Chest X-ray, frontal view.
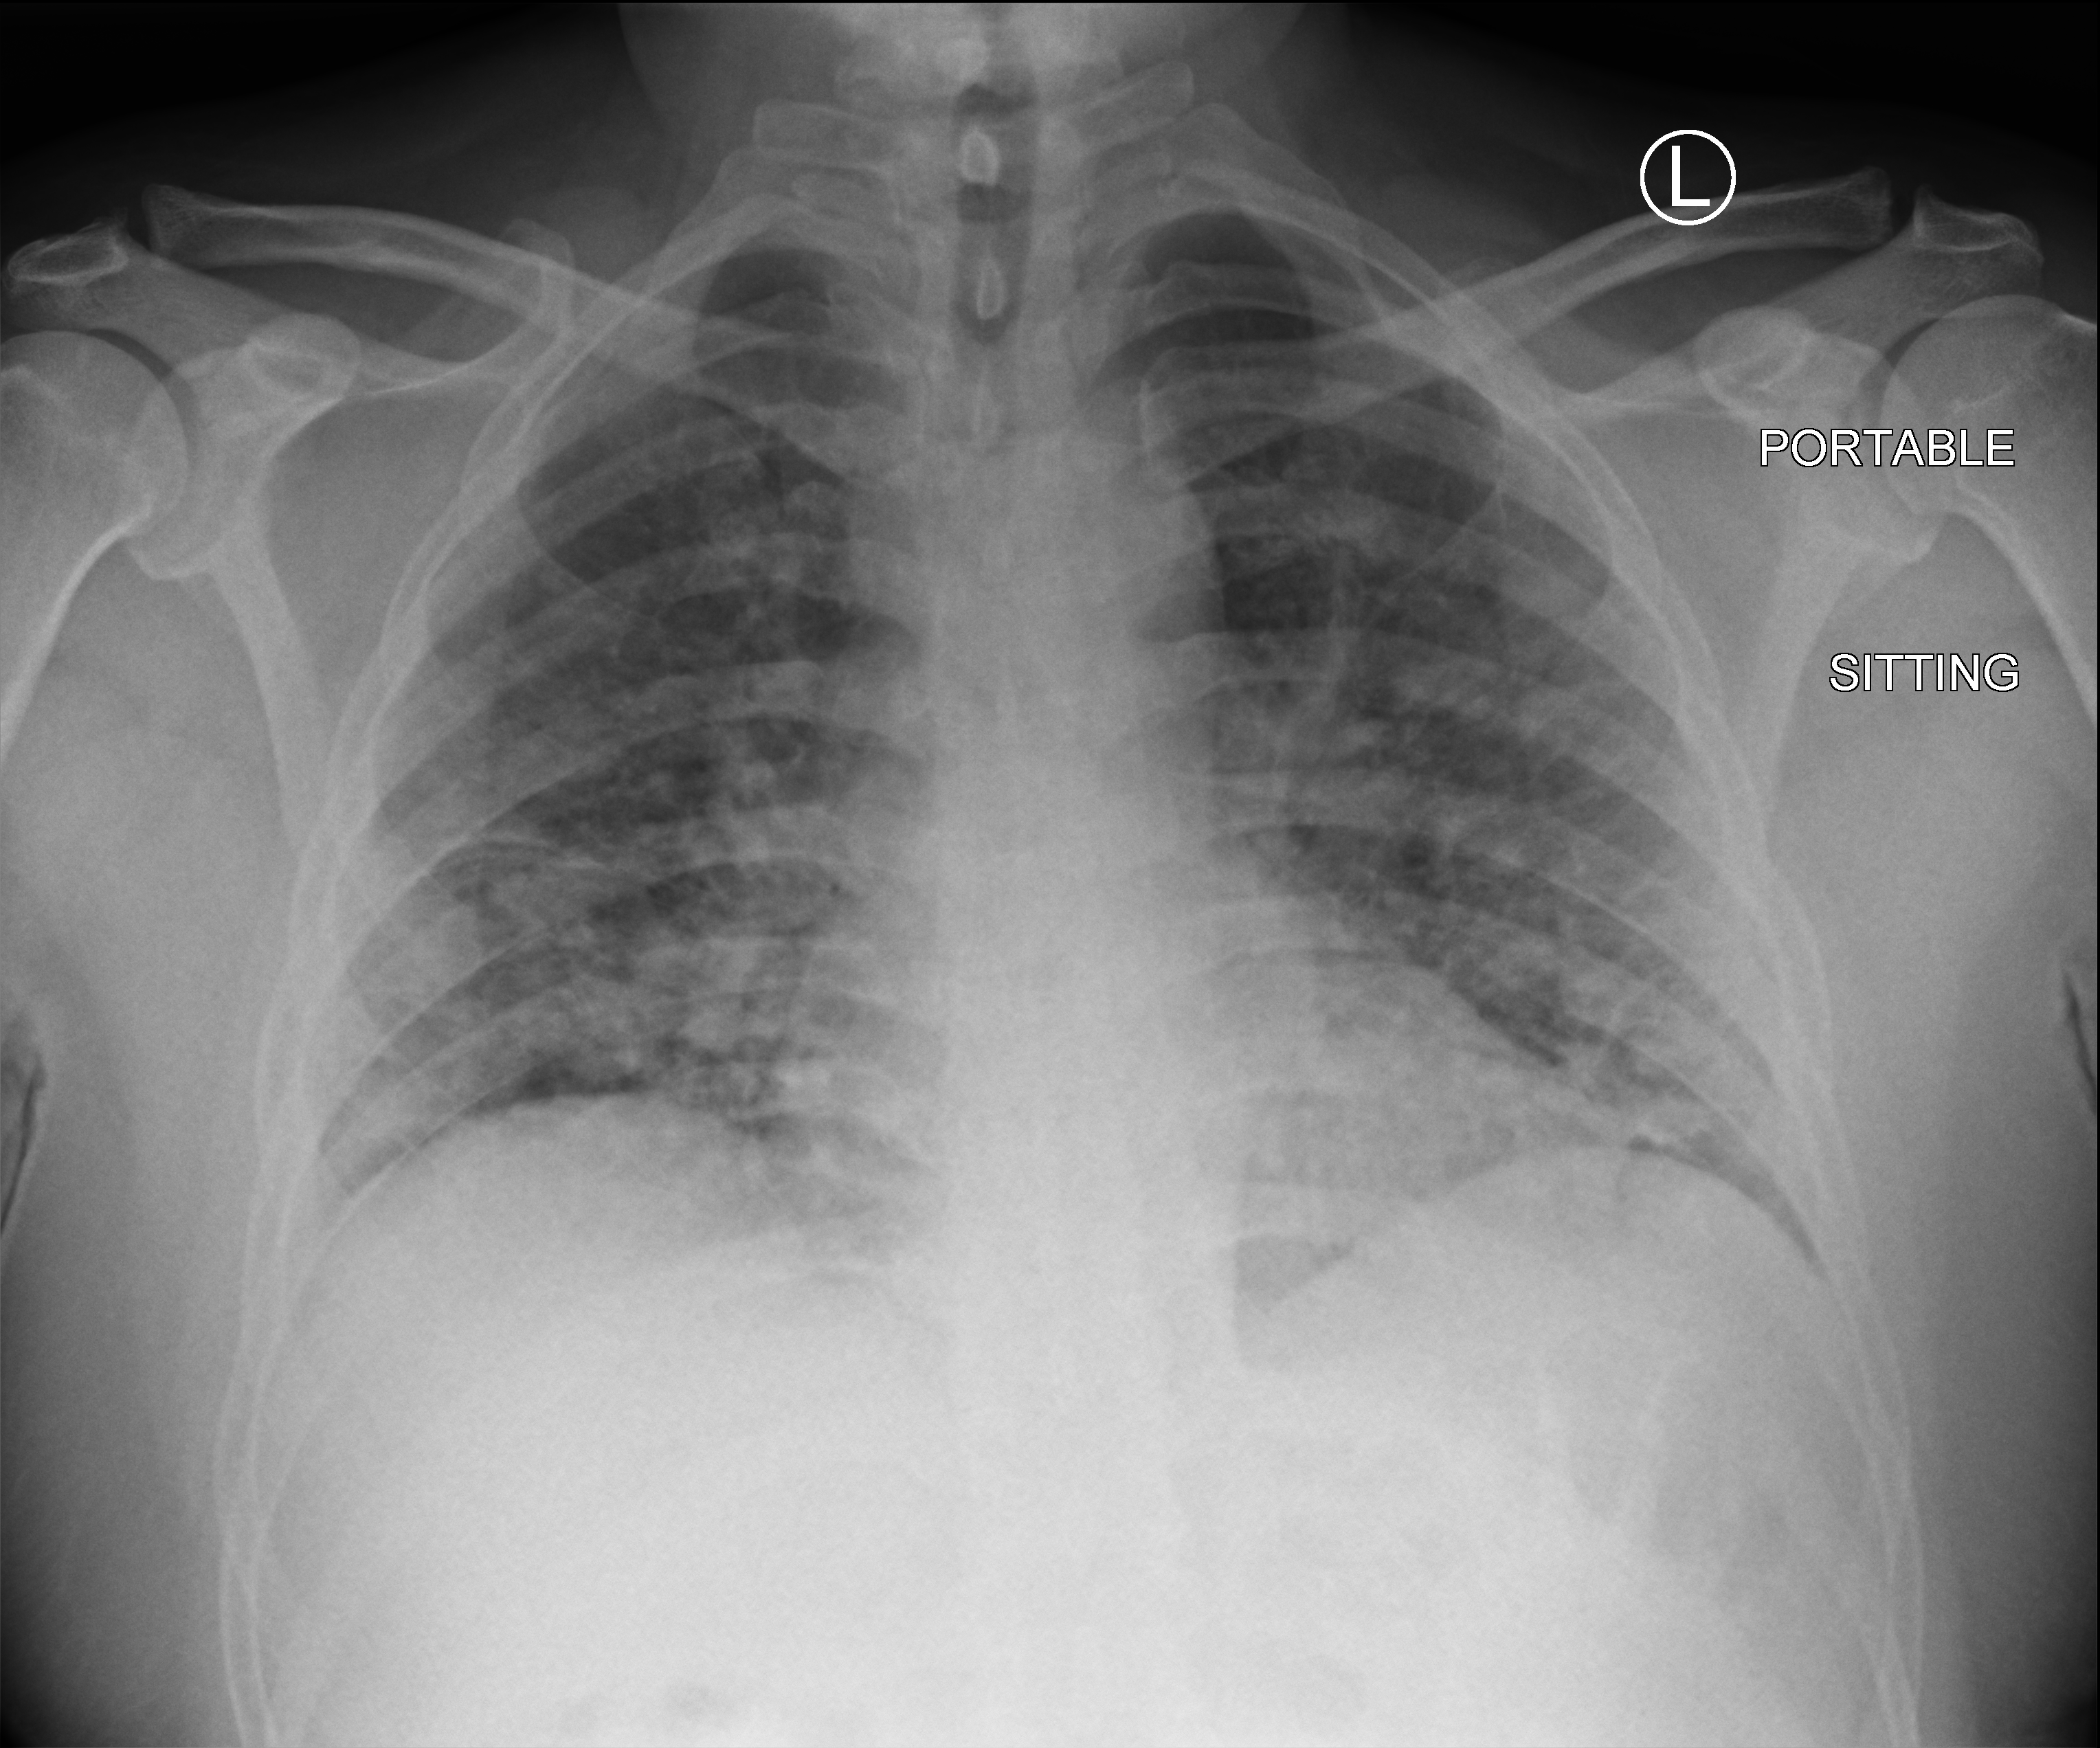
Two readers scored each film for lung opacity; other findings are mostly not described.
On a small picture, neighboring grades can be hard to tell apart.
Right lung: one reader saw mixed opacity, mostly ground-glass, involving over 75%; the other saw mixed opacity, mostly consolidation, involving over 75%. Left lung: one reader saw mixed opacity, mostly ground-glass, involving over 75%; the other saw mixed opacity, mostly consolidation, involving over 75%.